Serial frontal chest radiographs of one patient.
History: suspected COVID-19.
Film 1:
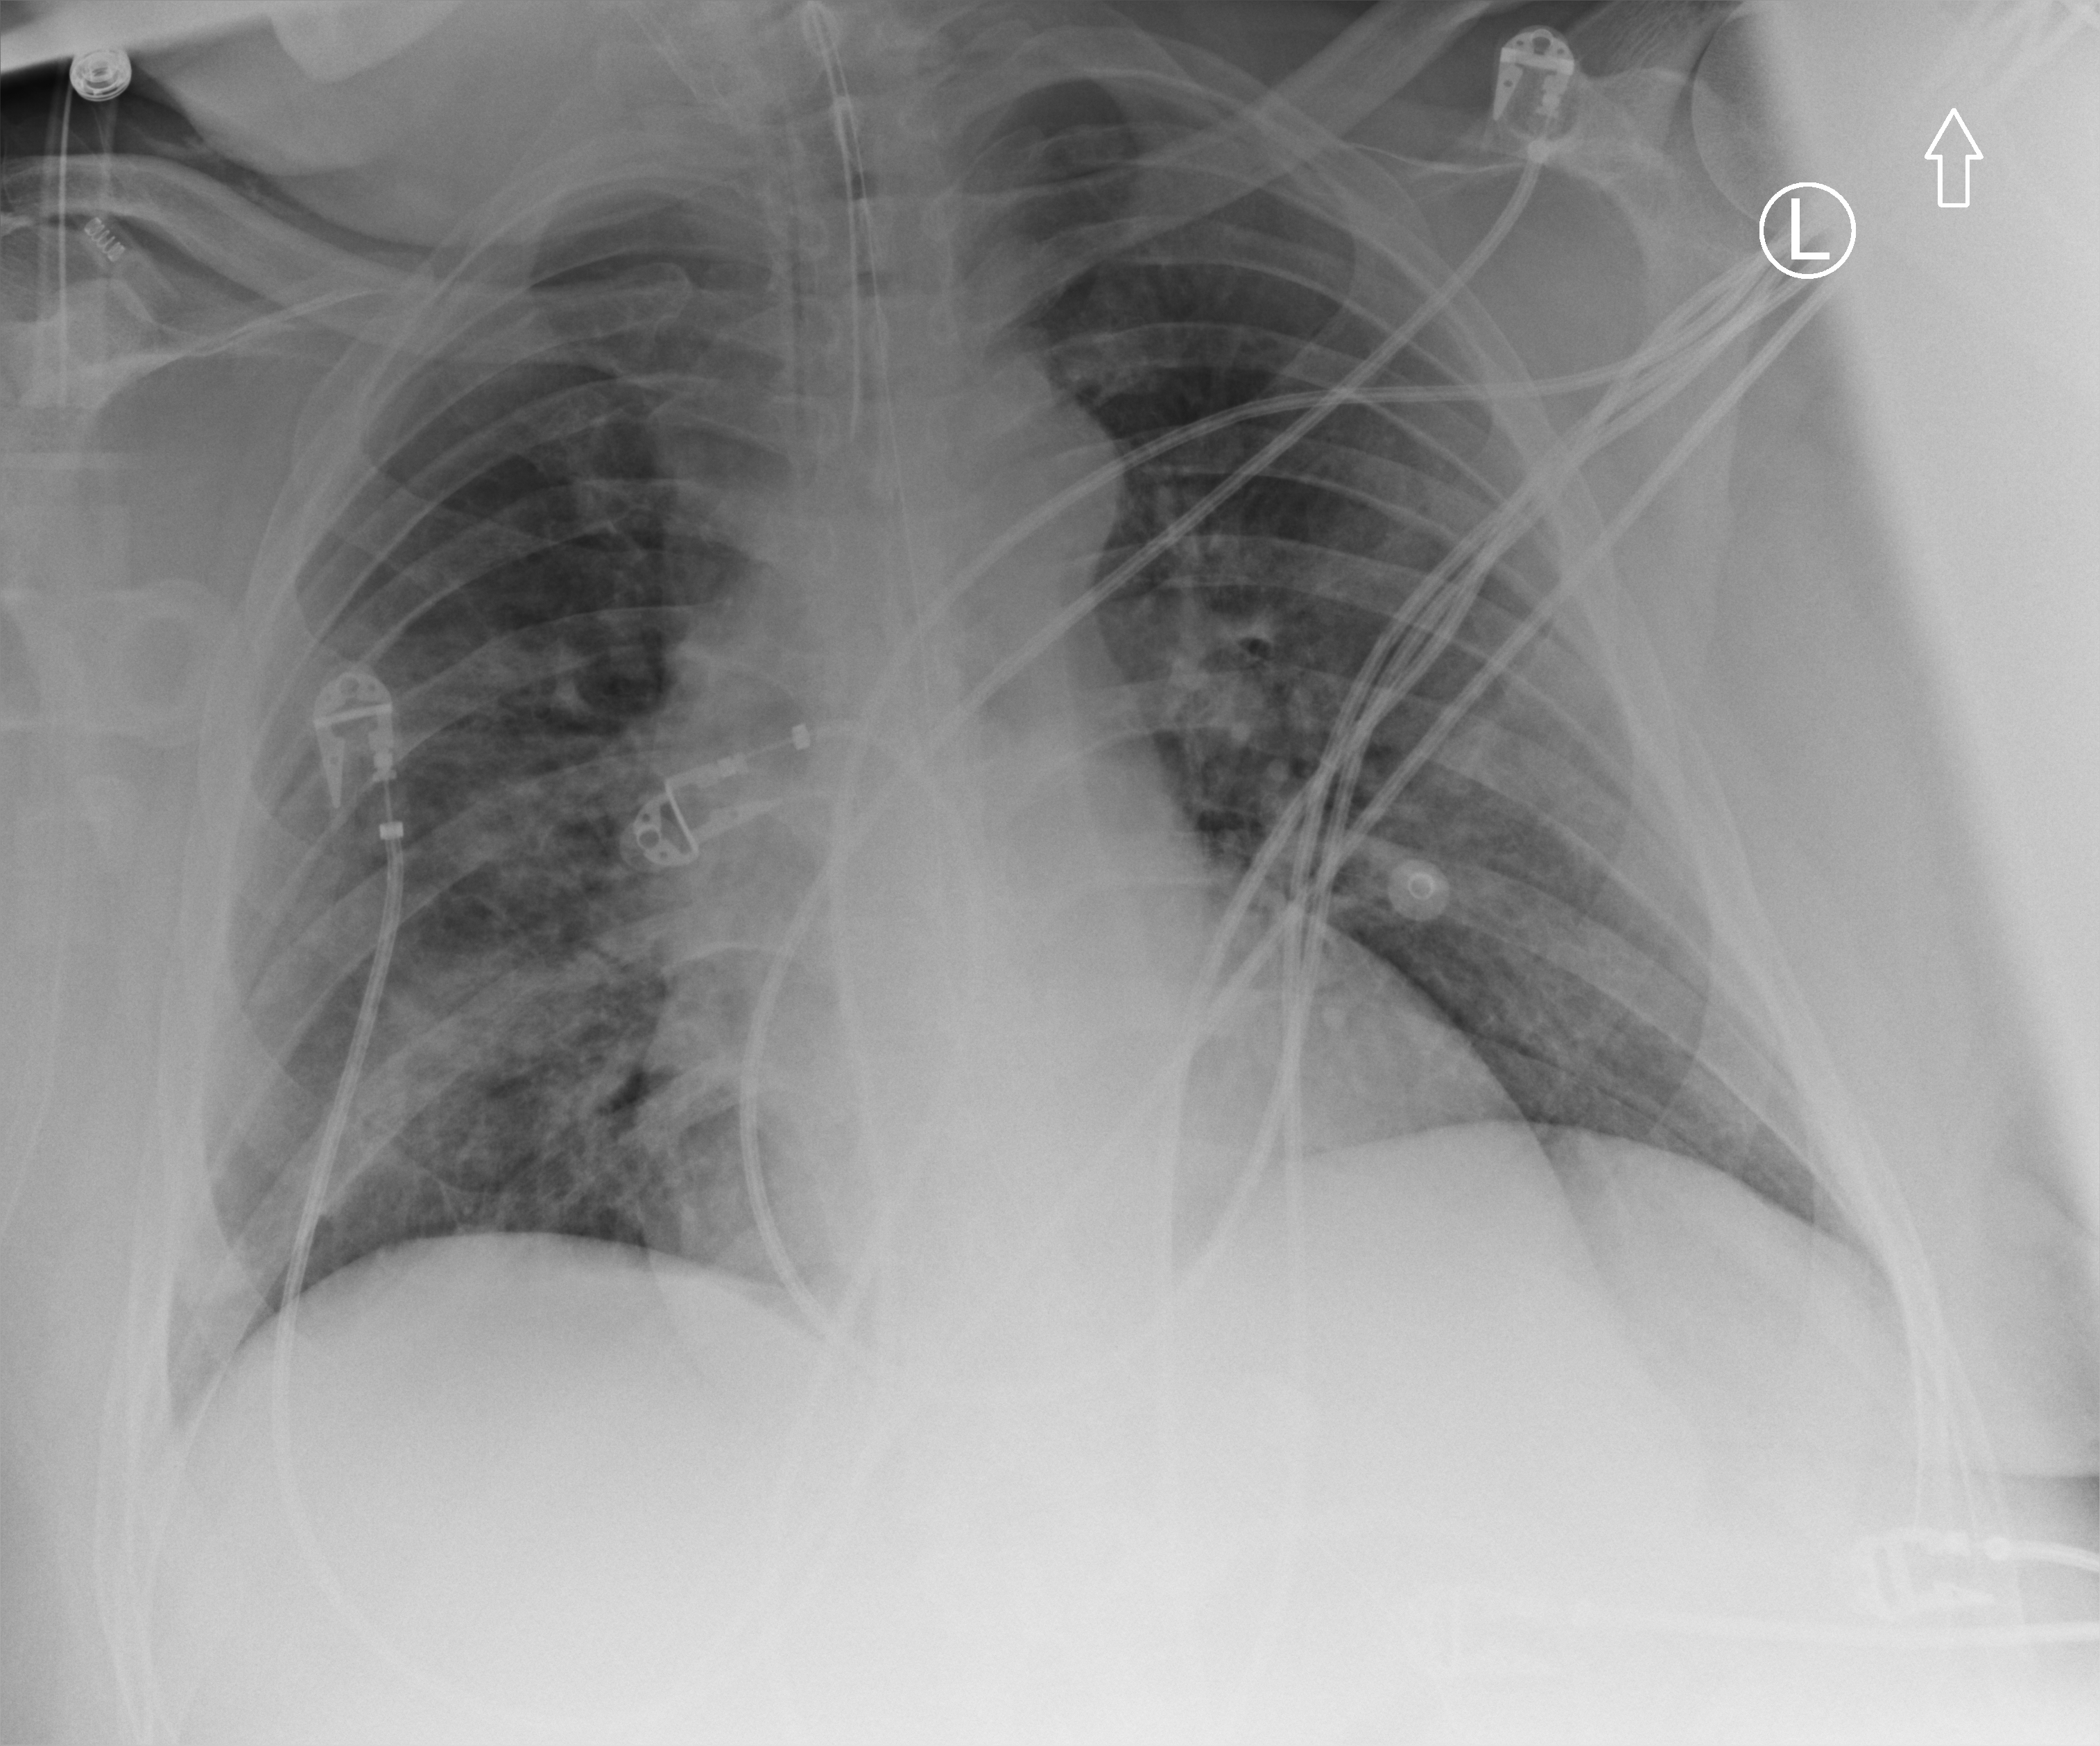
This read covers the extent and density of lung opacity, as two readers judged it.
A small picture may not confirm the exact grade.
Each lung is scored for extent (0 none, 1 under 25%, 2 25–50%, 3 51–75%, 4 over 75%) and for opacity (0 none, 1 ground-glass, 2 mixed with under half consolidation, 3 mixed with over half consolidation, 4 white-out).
Reader 1: extent right 3, left 2 (total 5); opacity right 2, left 1 (total 3).
Reader 2: extent right 3, left 3 (total 6); opacity right 2, left 2 (total 4).
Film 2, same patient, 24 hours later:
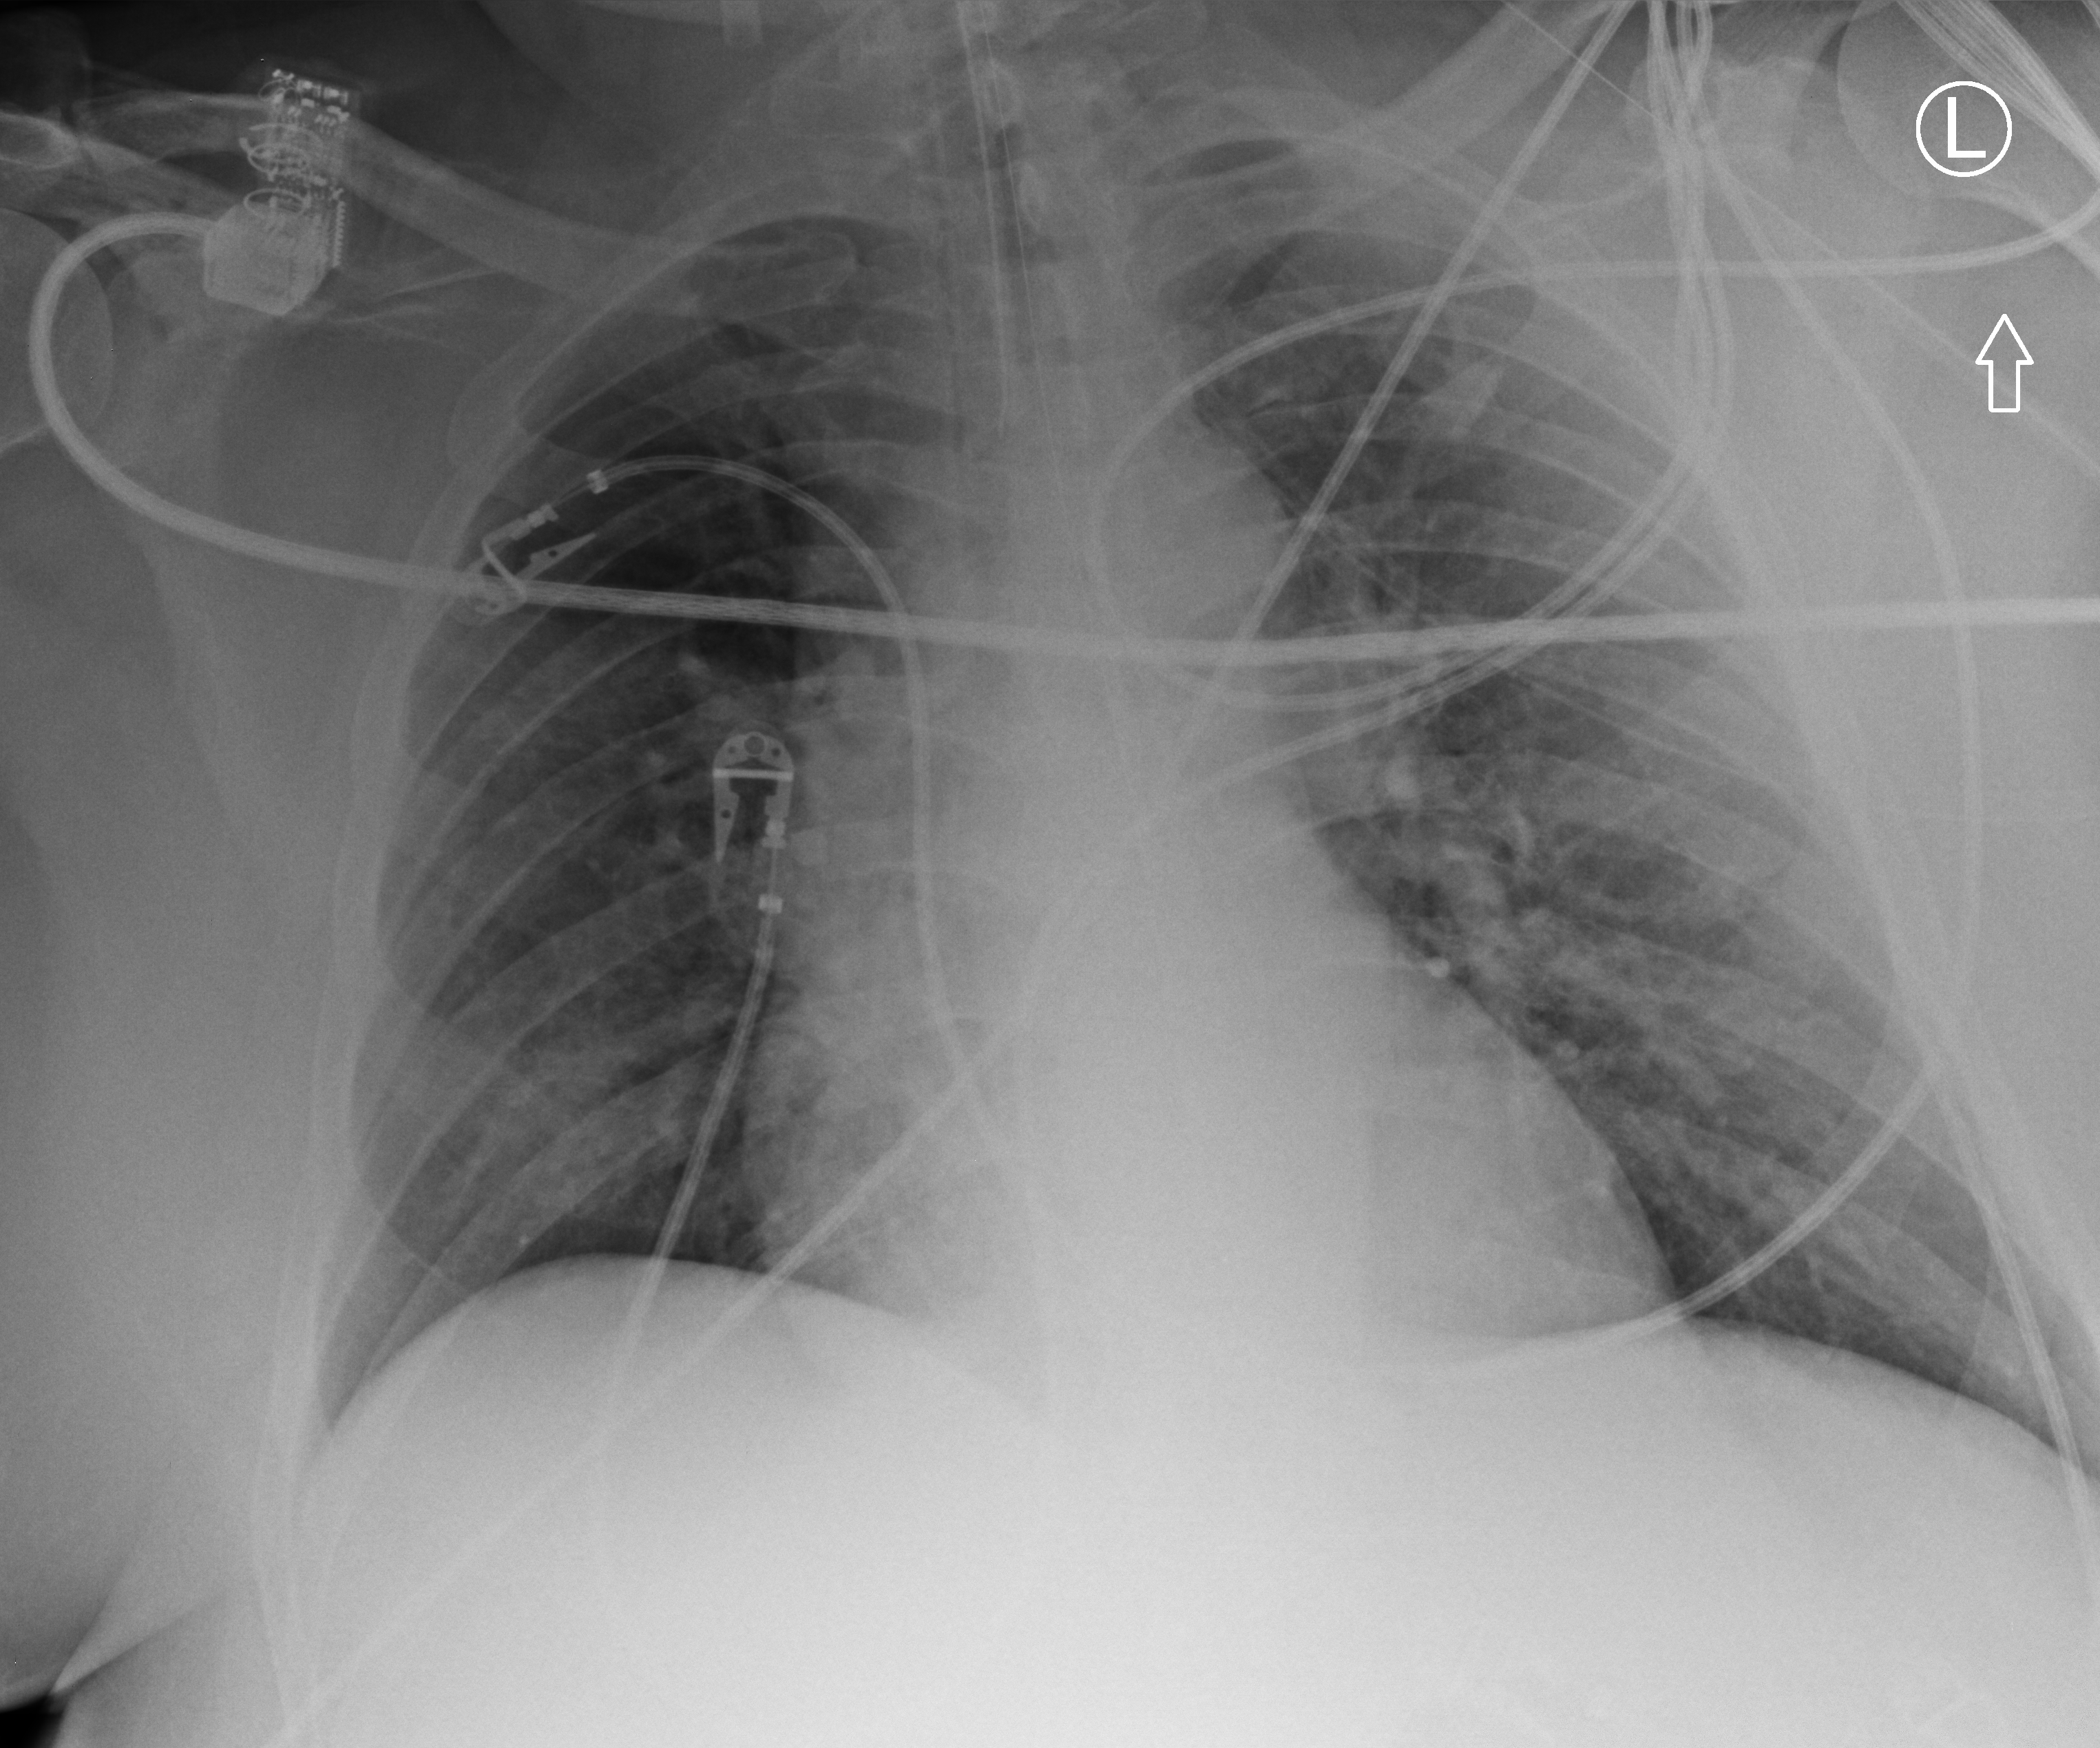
Reader 1: extent right 3, left 2 (total 5); opacity right 1, left 1 (total 2).
Reader 2: extent right 3, left 3 (total 6); opacity right 2, left 2 (total 4).
Mean total extent is 5.5 of 8 on both the first and the last film.